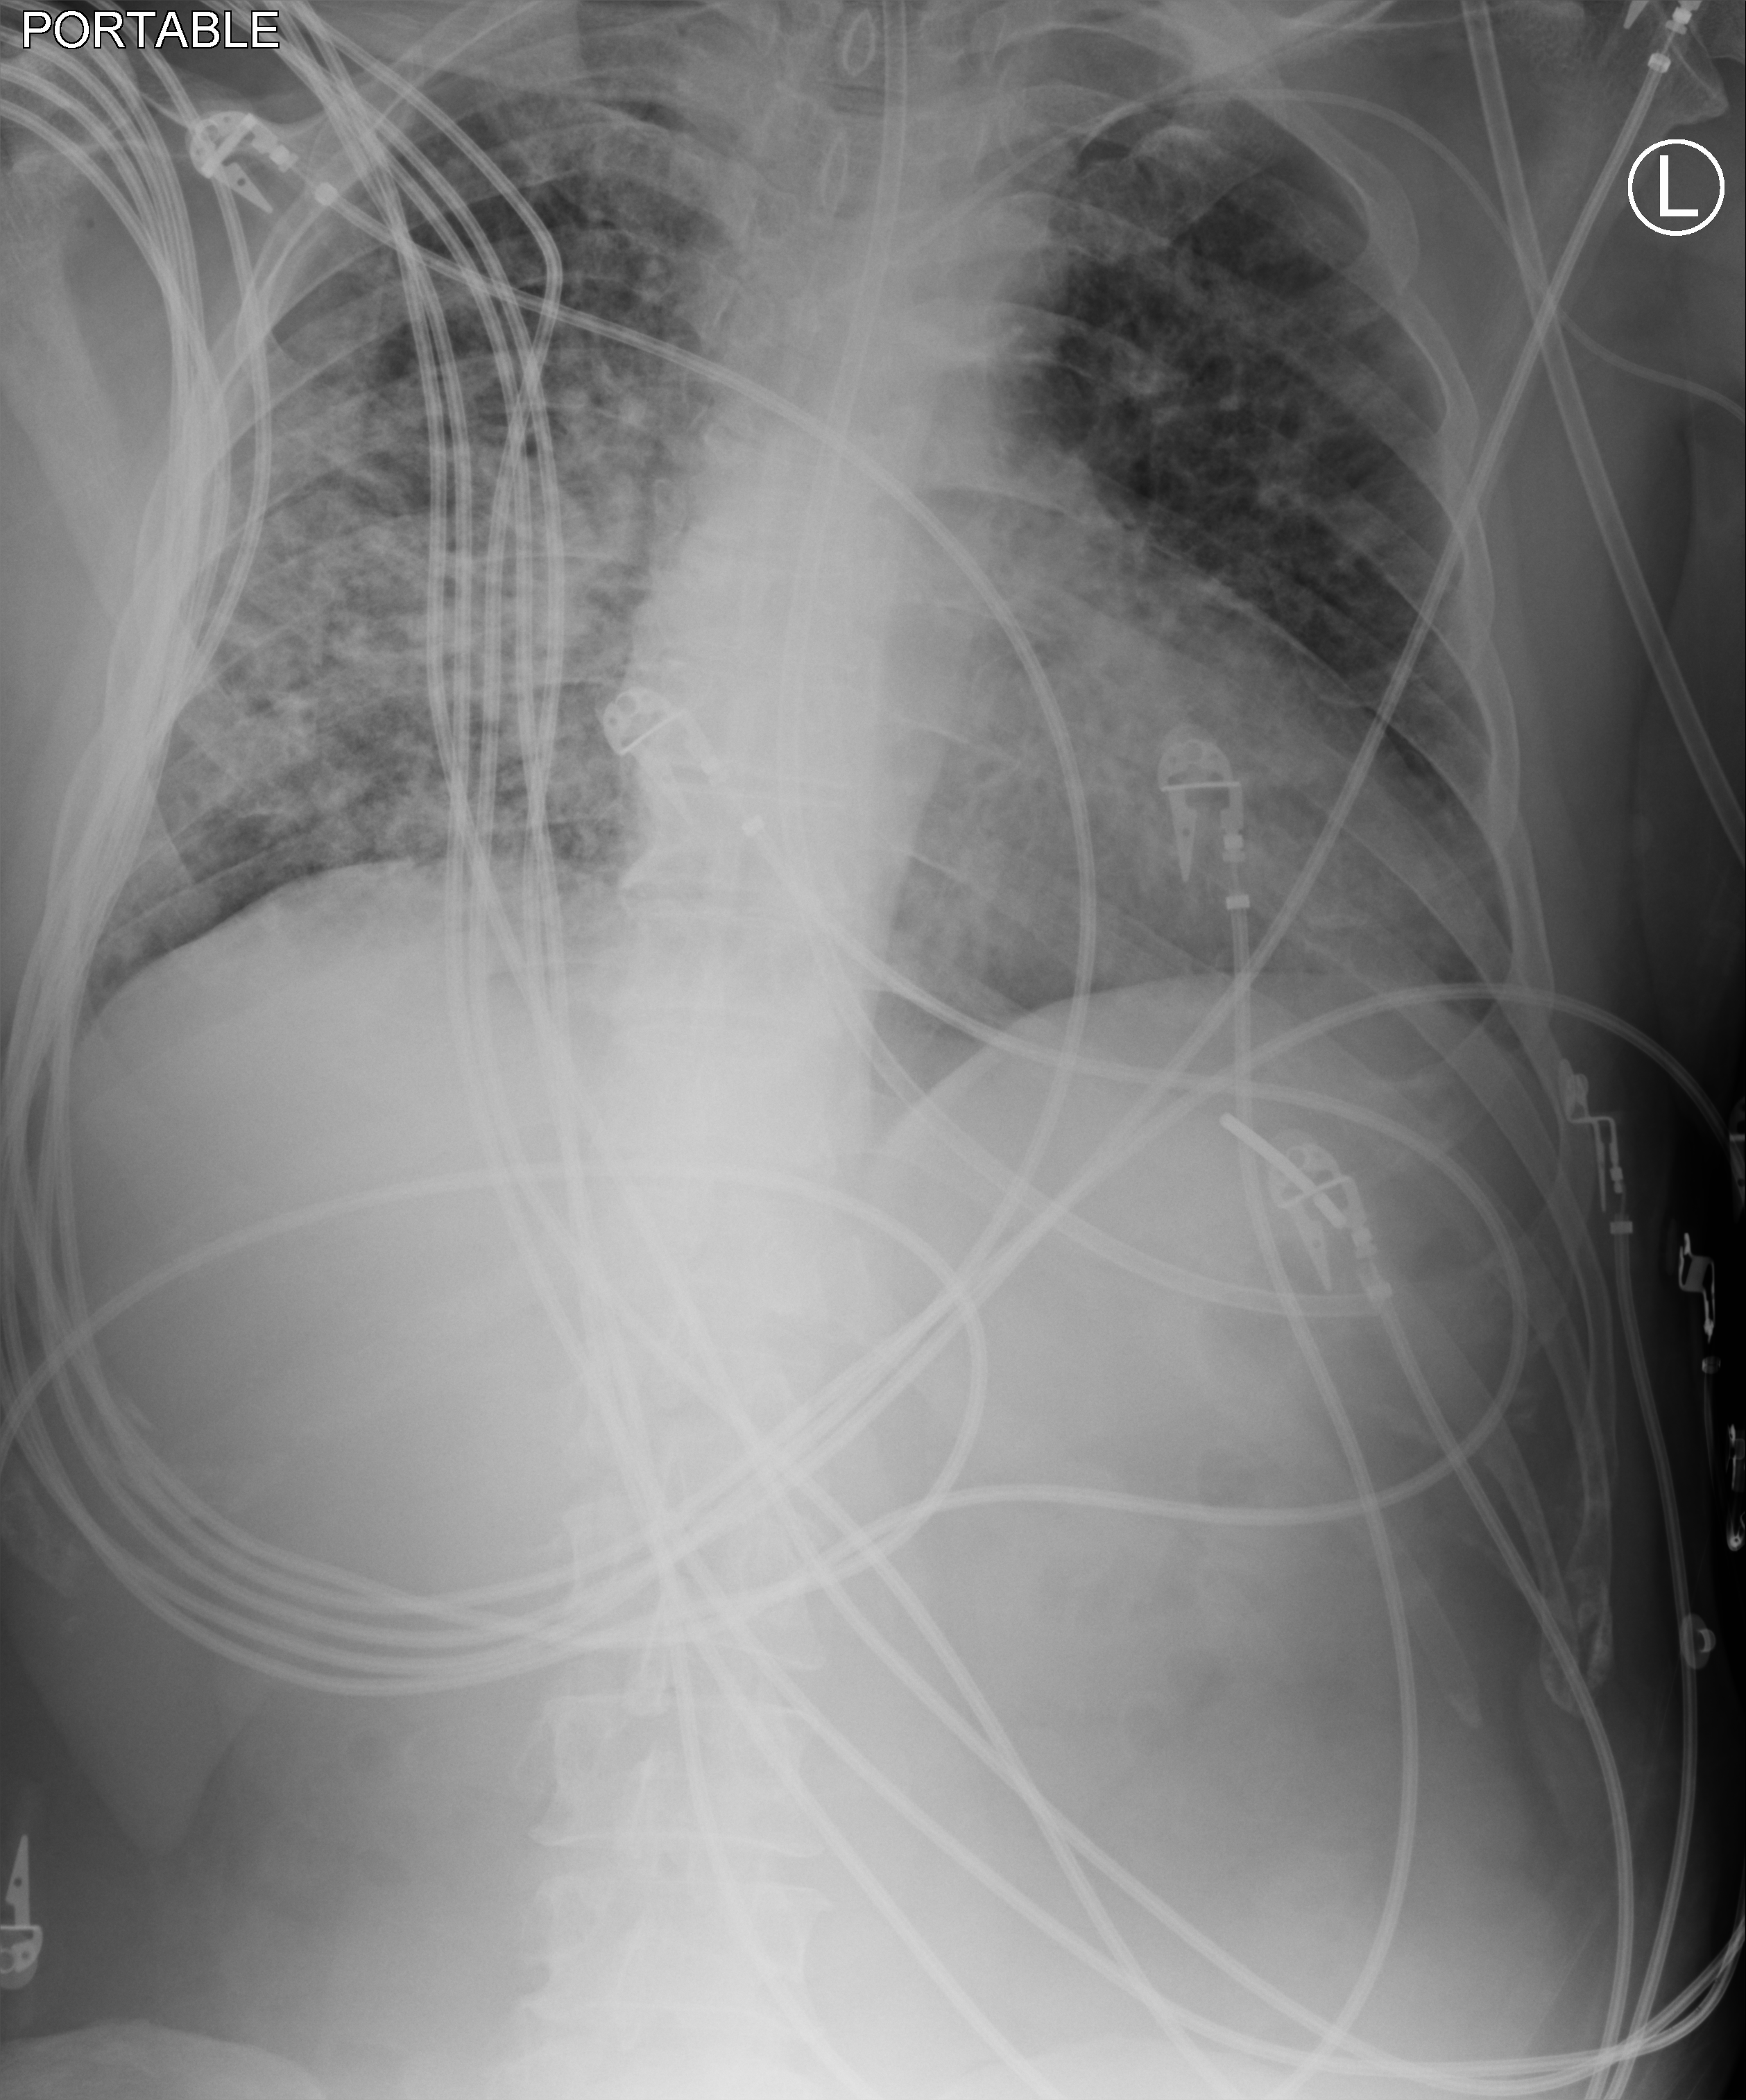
Frontal chest radiograph.
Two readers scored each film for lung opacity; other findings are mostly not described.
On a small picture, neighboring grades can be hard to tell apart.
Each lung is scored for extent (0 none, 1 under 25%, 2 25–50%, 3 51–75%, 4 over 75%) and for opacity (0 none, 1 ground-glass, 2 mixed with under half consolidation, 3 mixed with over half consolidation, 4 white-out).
{"reads": [{"right_extent": 4, "right_opacity": 3, "left_extent": 4, "left_opacity": 2}, {"right_extent": 3, "right_opacity": 3, "left_extent": 4, "left_opacity": 2}]}